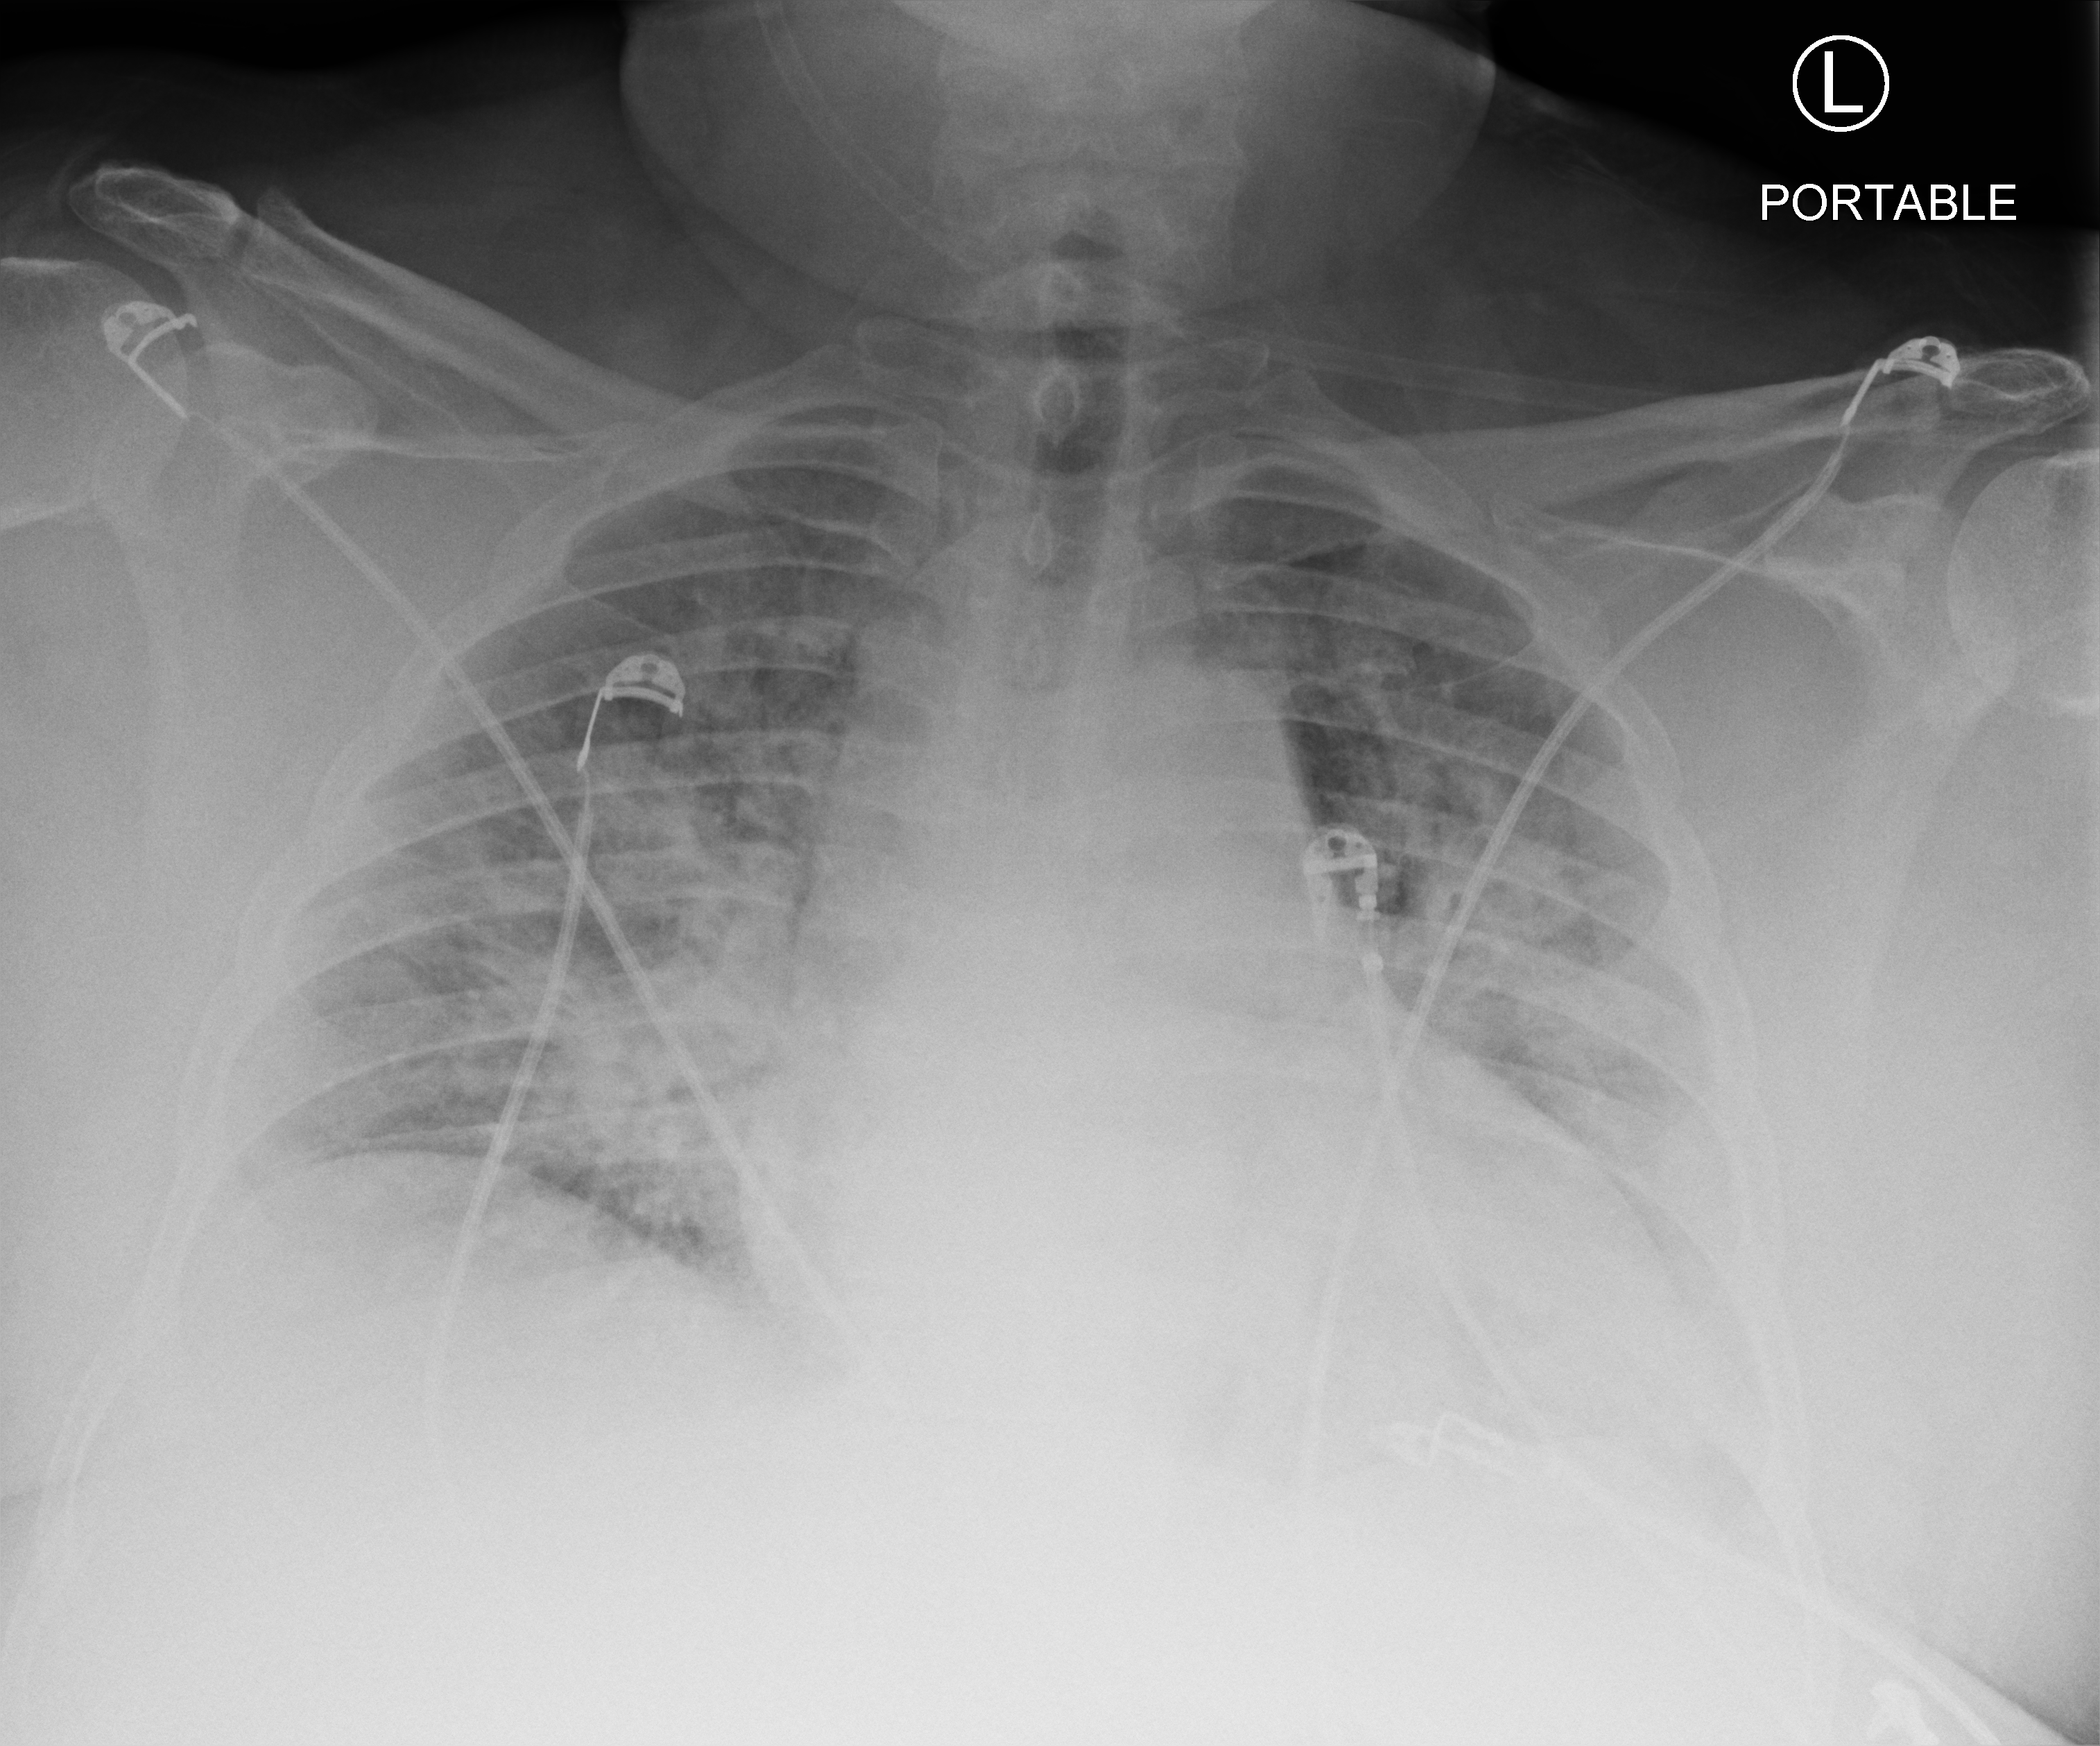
Frontal chest radiograph.
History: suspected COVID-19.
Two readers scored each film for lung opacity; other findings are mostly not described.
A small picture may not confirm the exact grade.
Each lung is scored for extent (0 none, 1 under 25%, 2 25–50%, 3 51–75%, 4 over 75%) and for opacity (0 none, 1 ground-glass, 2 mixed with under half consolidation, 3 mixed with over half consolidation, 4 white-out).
{"reads": [{"right_extent": 3, "right_opacity": 2, "left_extent": 4, "left_opacity": 3}, {"right_extent": 3, "right_opacity": 3, "left_extent": 3, "left_opacity": 3}]}